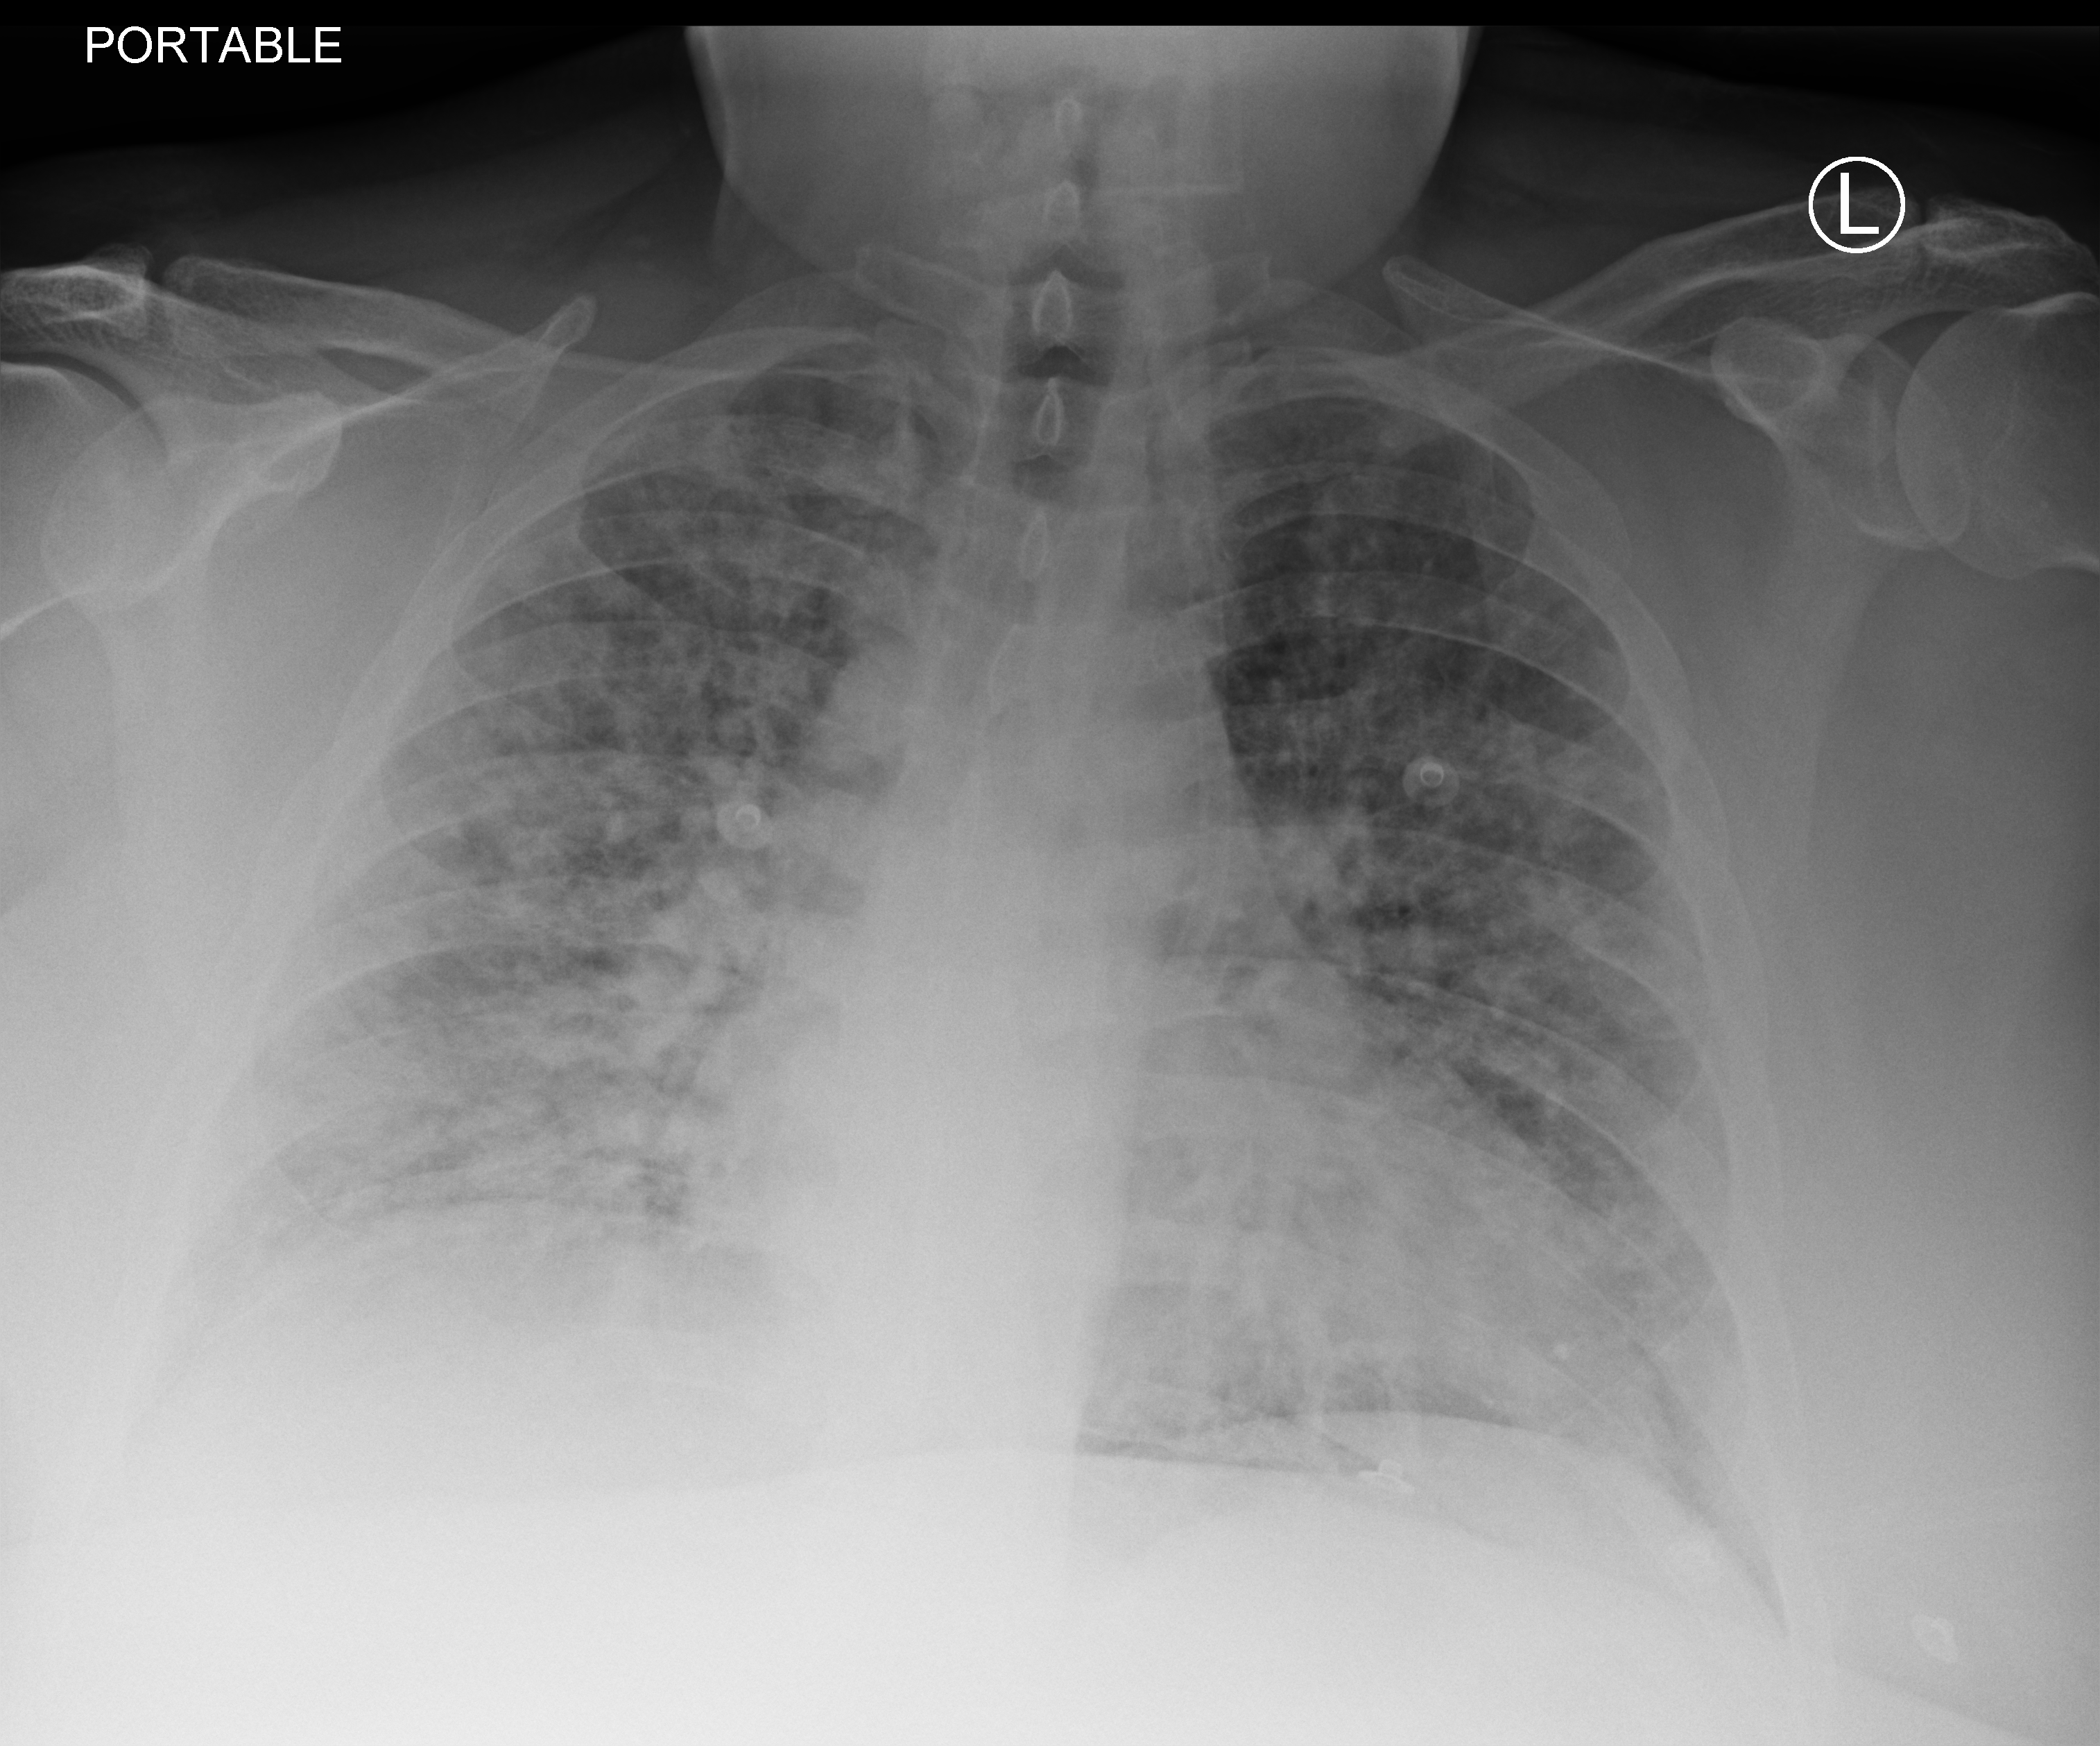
Chest X-ray, frontal view.
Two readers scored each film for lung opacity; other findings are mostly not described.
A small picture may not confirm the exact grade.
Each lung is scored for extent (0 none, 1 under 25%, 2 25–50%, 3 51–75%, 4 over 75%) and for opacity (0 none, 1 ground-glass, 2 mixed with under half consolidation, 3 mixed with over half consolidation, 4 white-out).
Reader 1: extent right 4, left 4 (total 8); opacity right 3, left 2 (total 5).
Reader 2: extent right 4, left 4 (total 8); opacity right 2, left 2 (total 4).